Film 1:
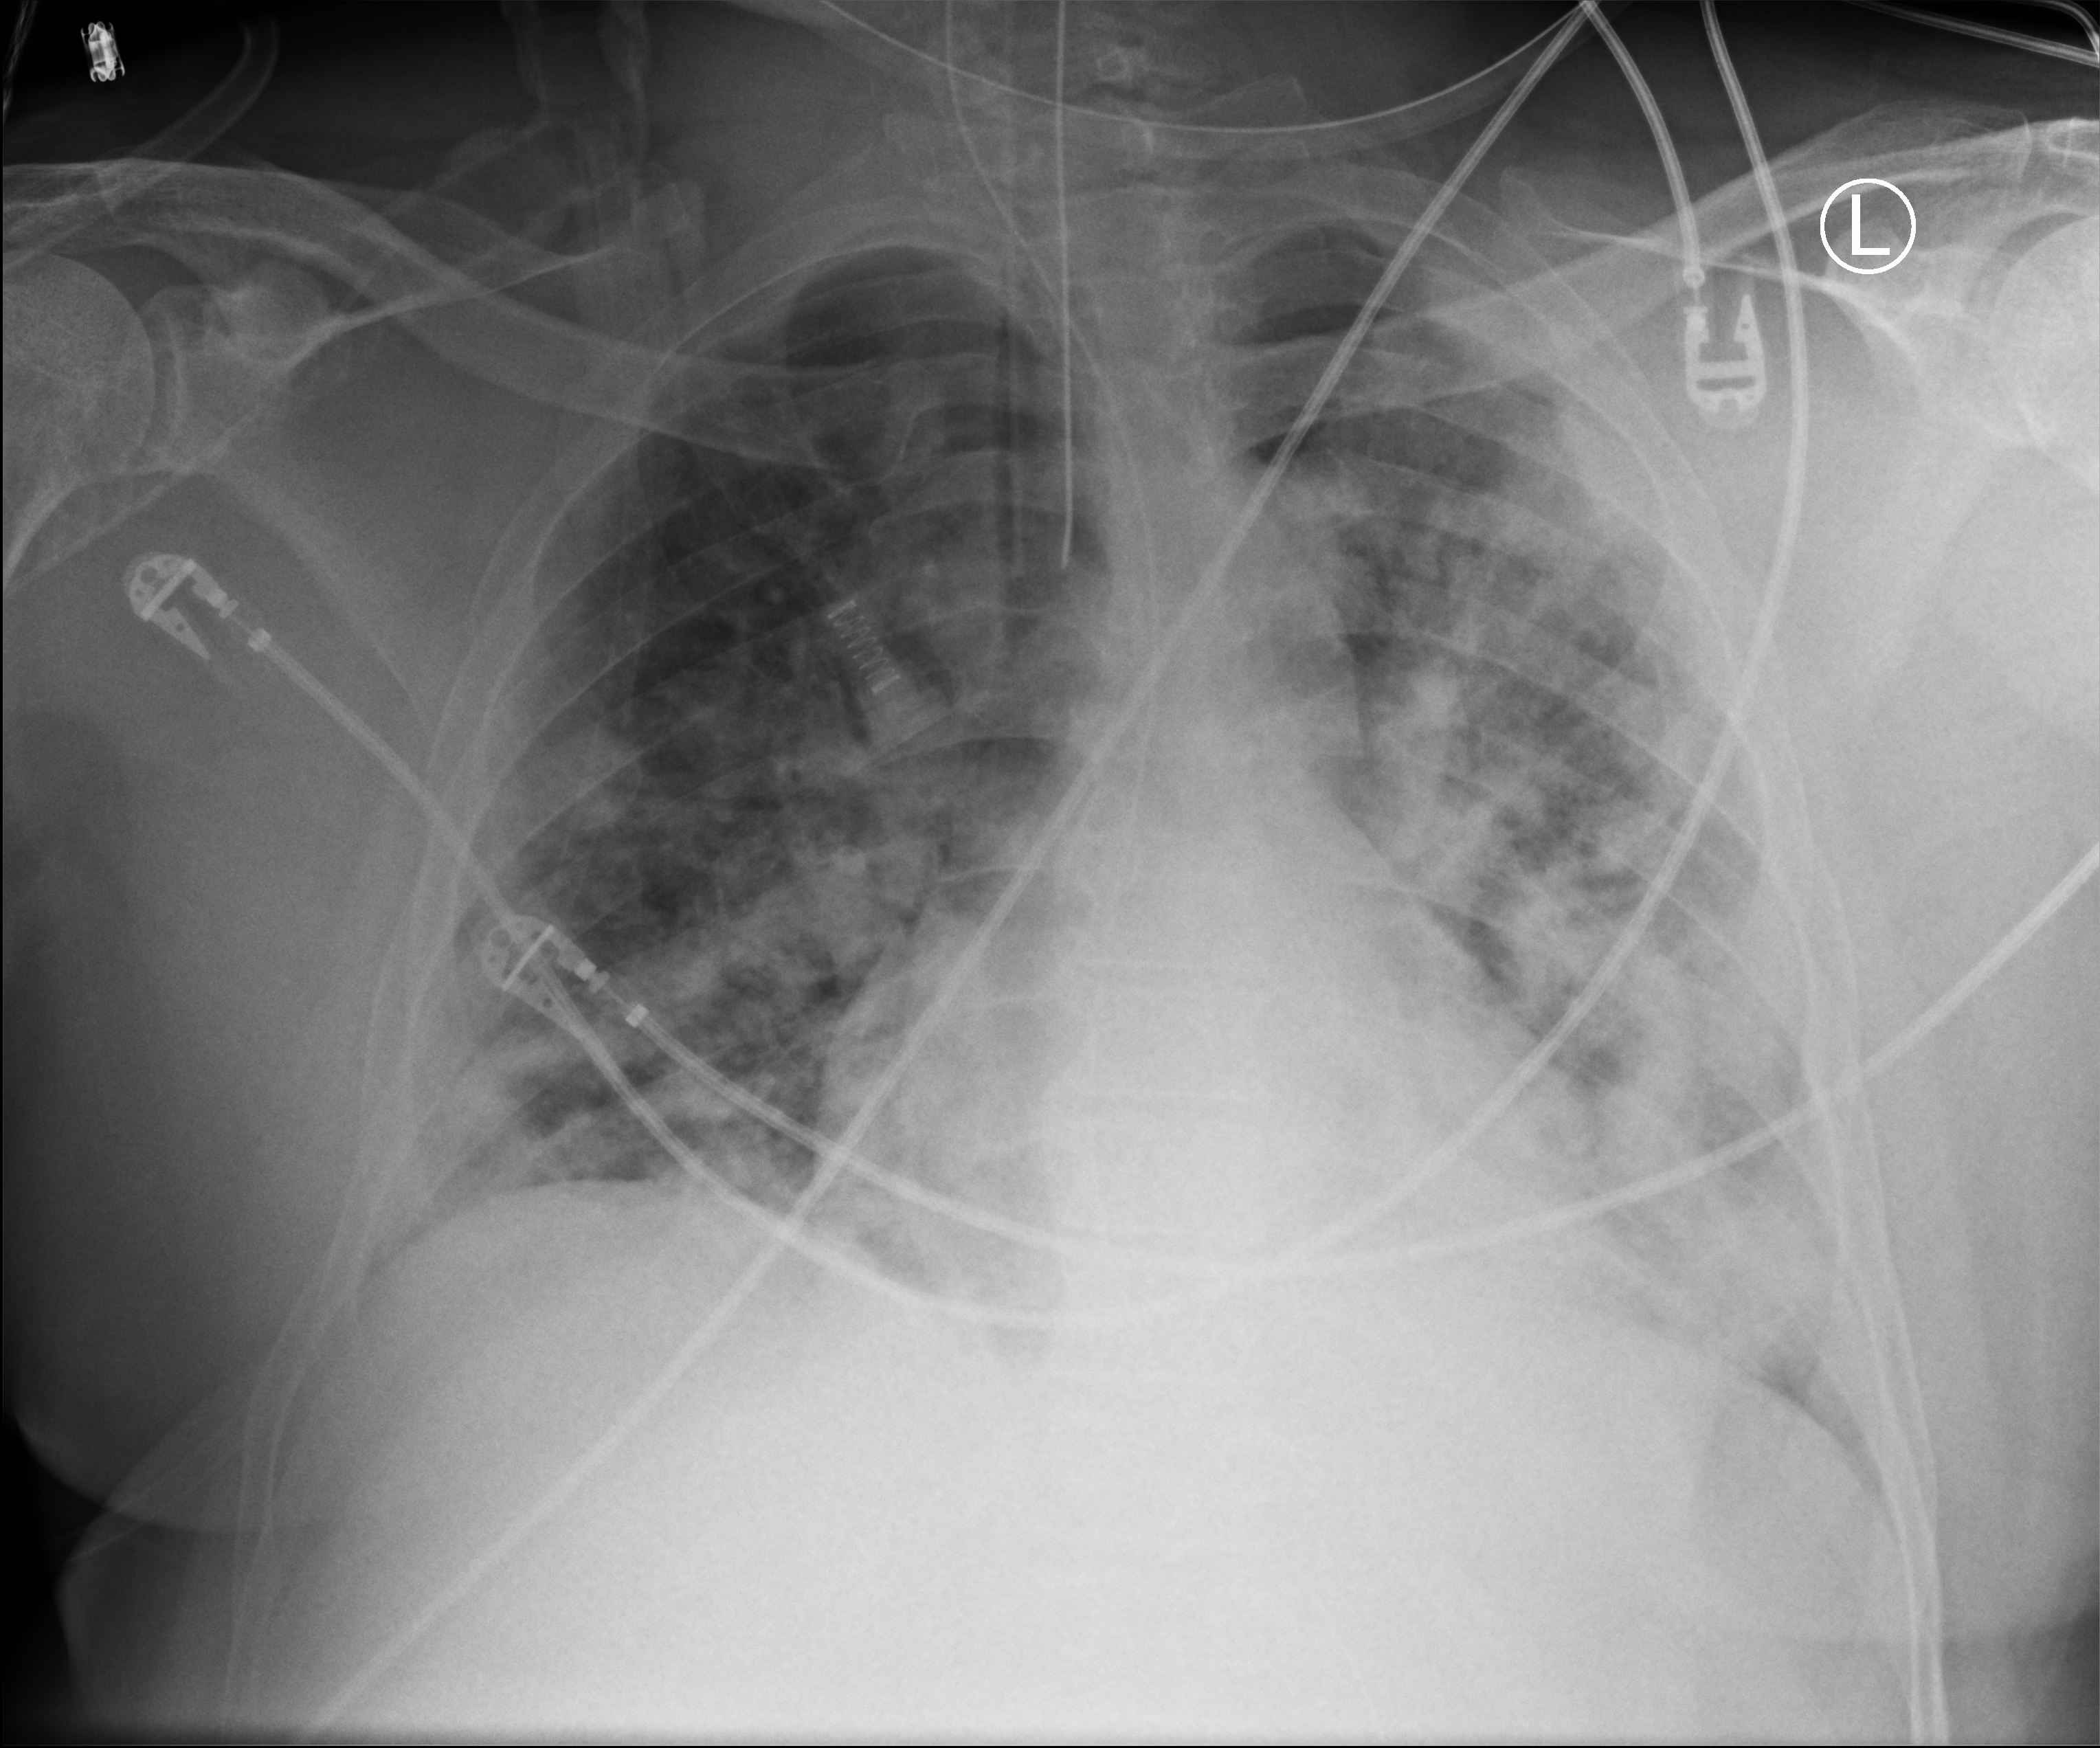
Chest X-ray, frontal view.
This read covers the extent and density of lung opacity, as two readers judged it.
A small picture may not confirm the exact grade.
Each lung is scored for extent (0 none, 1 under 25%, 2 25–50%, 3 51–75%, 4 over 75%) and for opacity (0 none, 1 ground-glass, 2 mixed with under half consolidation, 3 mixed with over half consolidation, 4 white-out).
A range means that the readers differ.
Right lung extent 3, opacity 2; left lung extent 4, opacity 3. Mean totals: extent 7 of 8, opacity 5 of 8.
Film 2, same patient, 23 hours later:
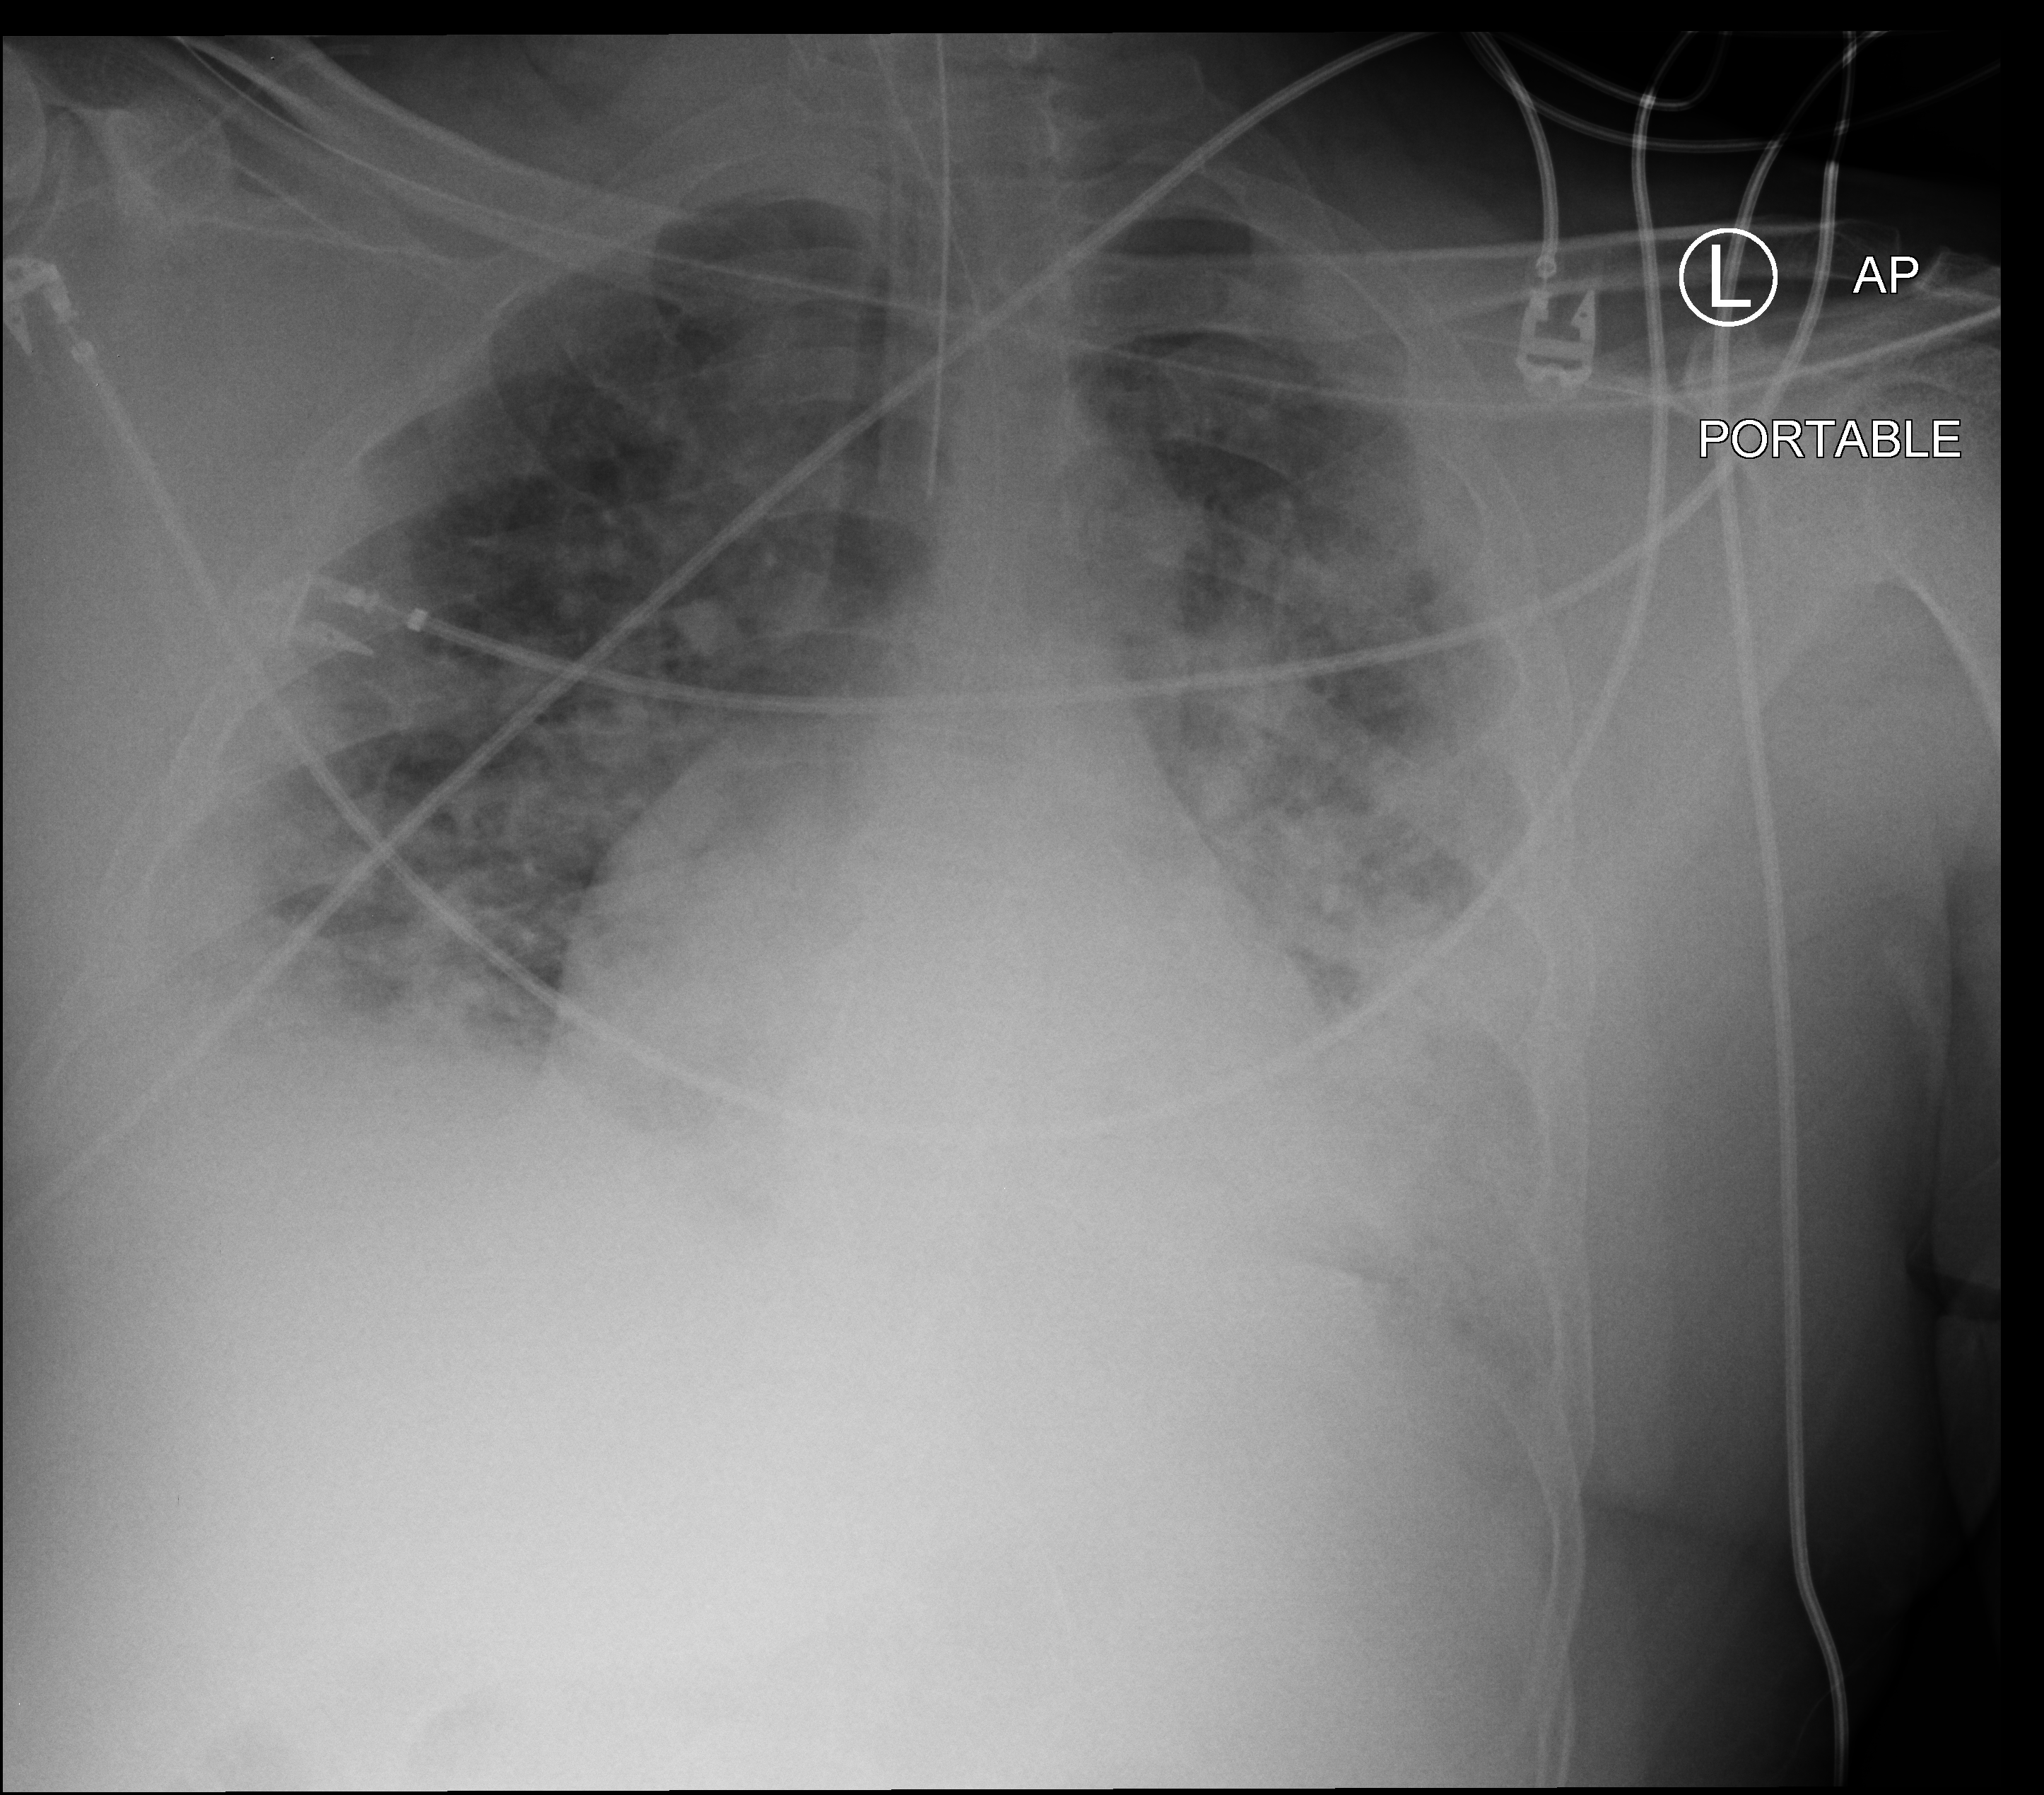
Right lung extent 4, opacity 2; left lung extent 4, opacity 3. Mean totals: extent 8 of 8, opacity 5 of 8.
From the first film to the last, mean total extent rose from 7 to 8 of 8.